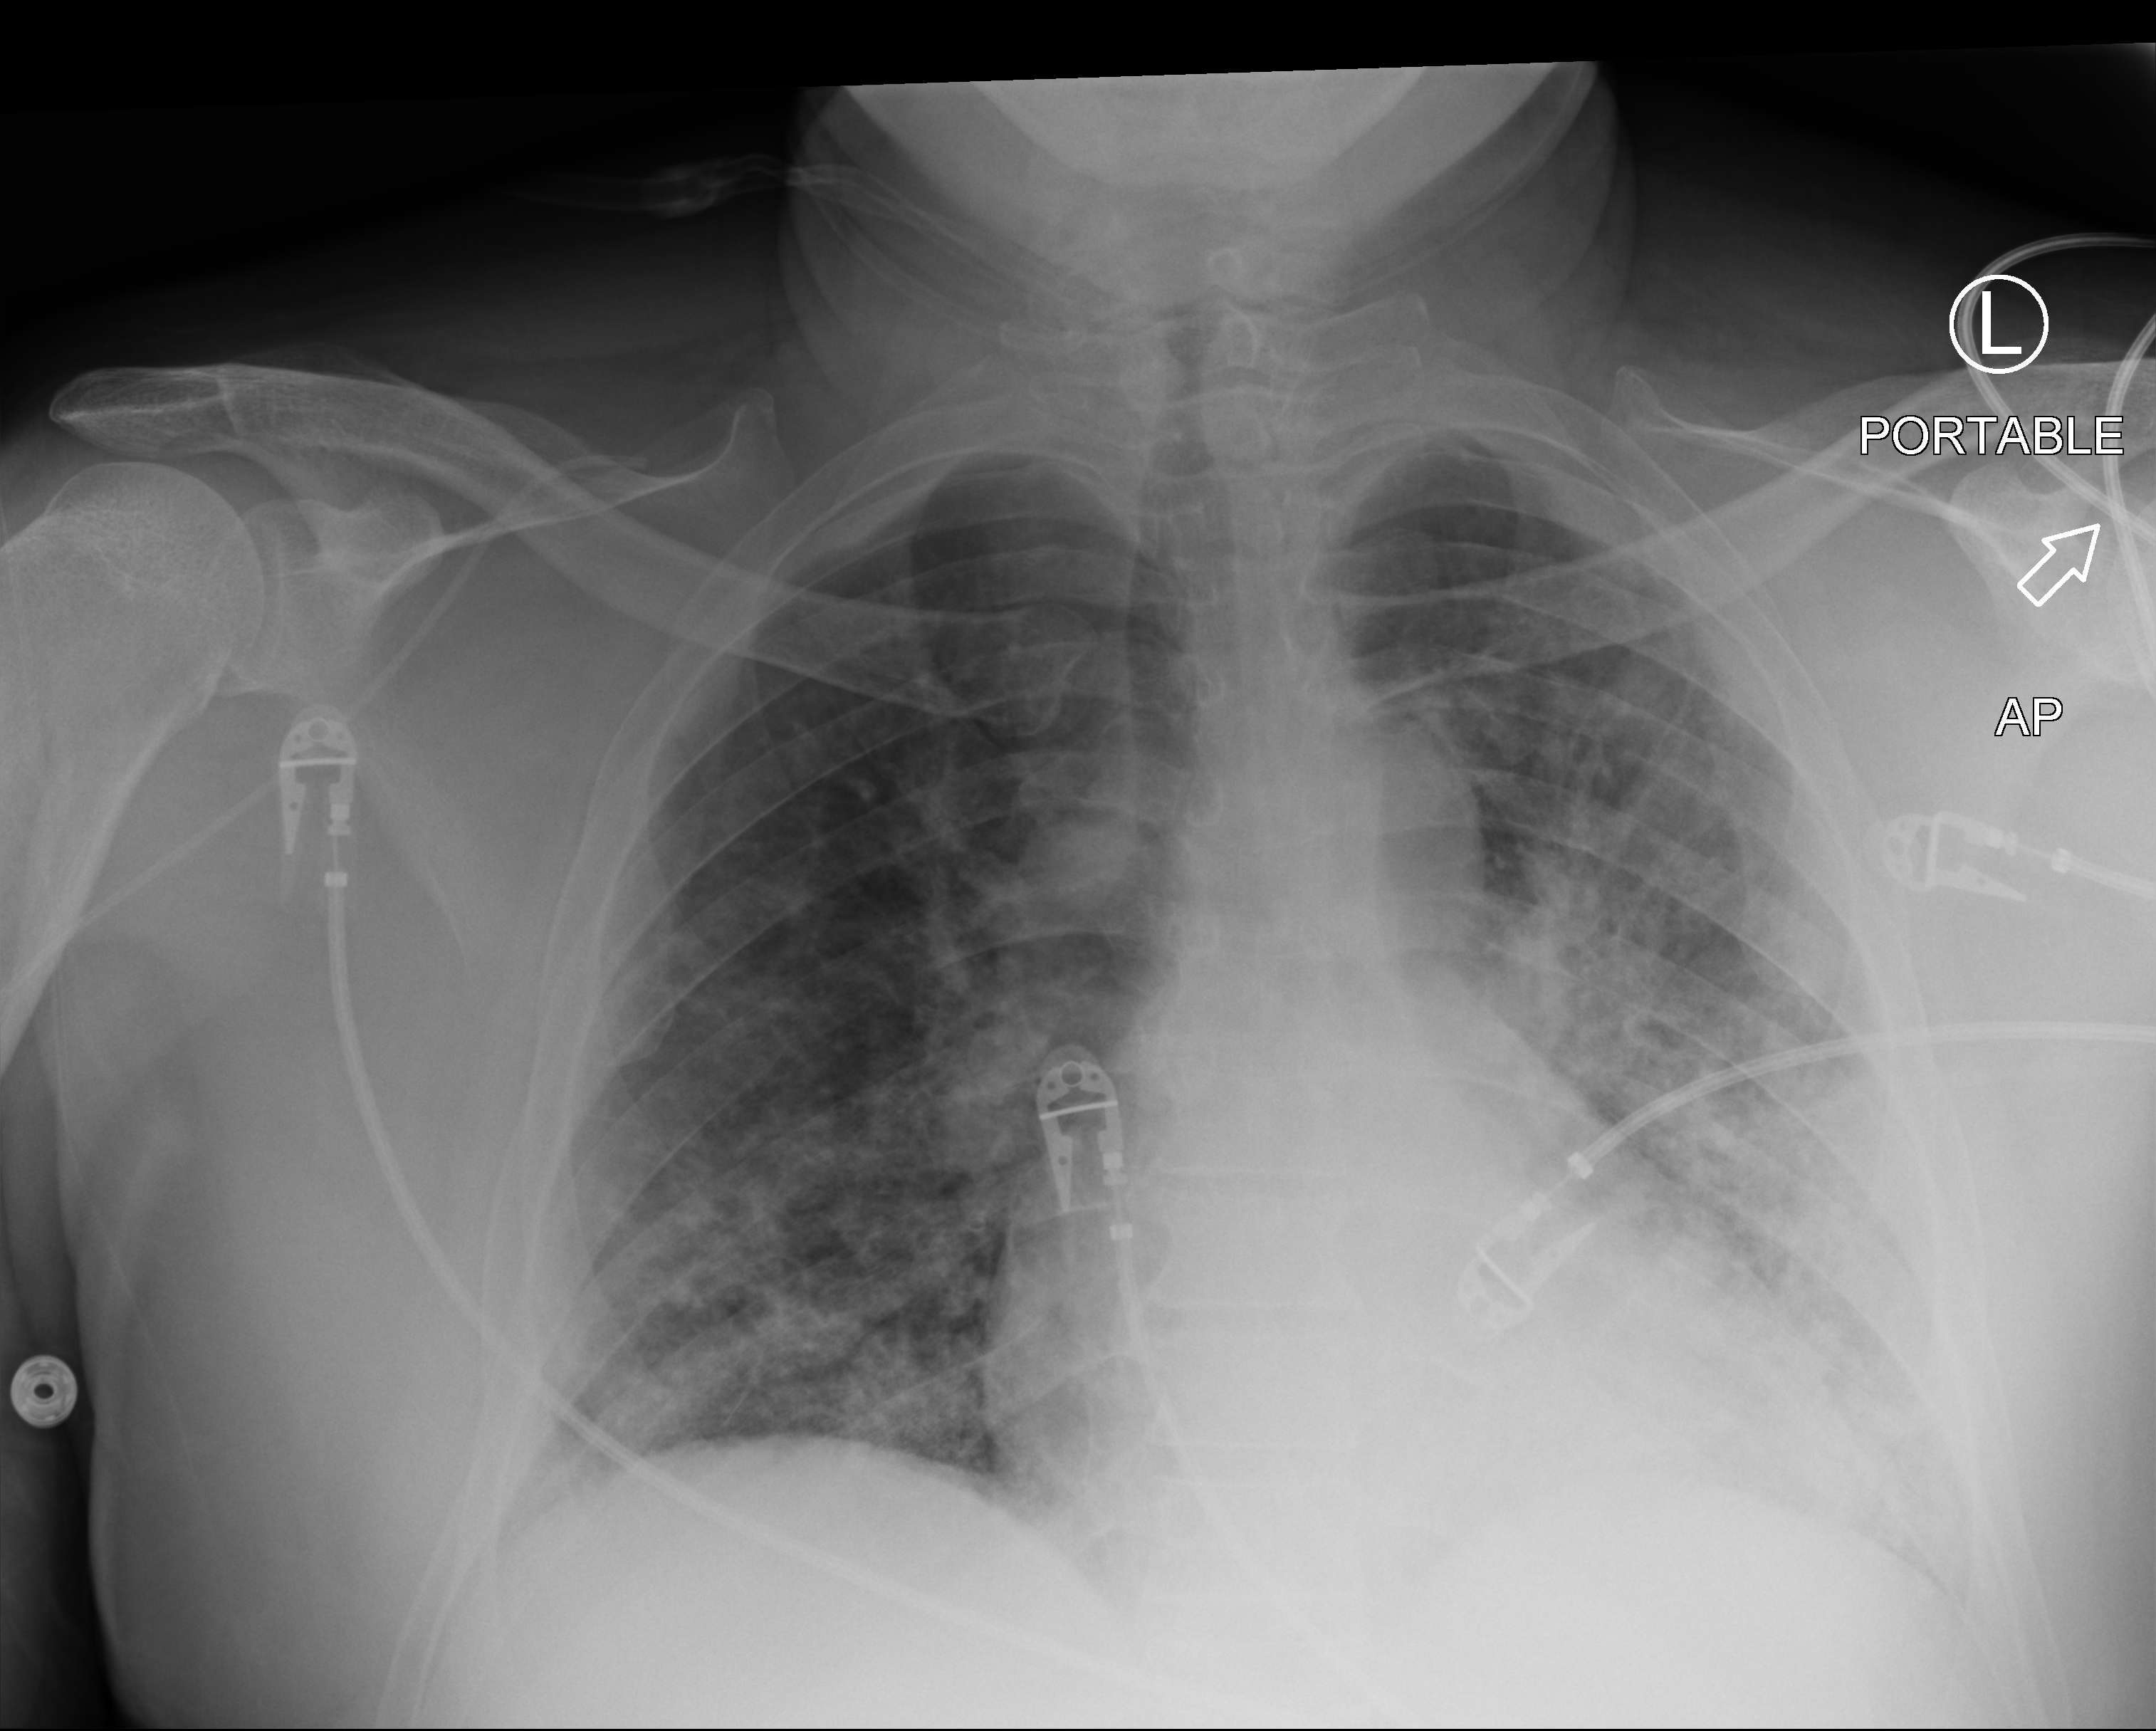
Frontal chest film.
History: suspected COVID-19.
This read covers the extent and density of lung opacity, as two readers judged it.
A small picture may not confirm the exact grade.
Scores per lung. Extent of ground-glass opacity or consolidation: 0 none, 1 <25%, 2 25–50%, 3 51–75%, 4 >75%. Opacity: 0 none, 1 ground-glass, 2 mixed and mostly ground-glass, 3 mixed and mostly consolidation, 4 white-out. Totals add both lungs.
Reader 1: extent right 3, left 4 (total 7); opacity right 2, left 3 (total 5).
Reader 2: extent right 3, left 4 (total 7); opacity right 2, left 3 (total 5).